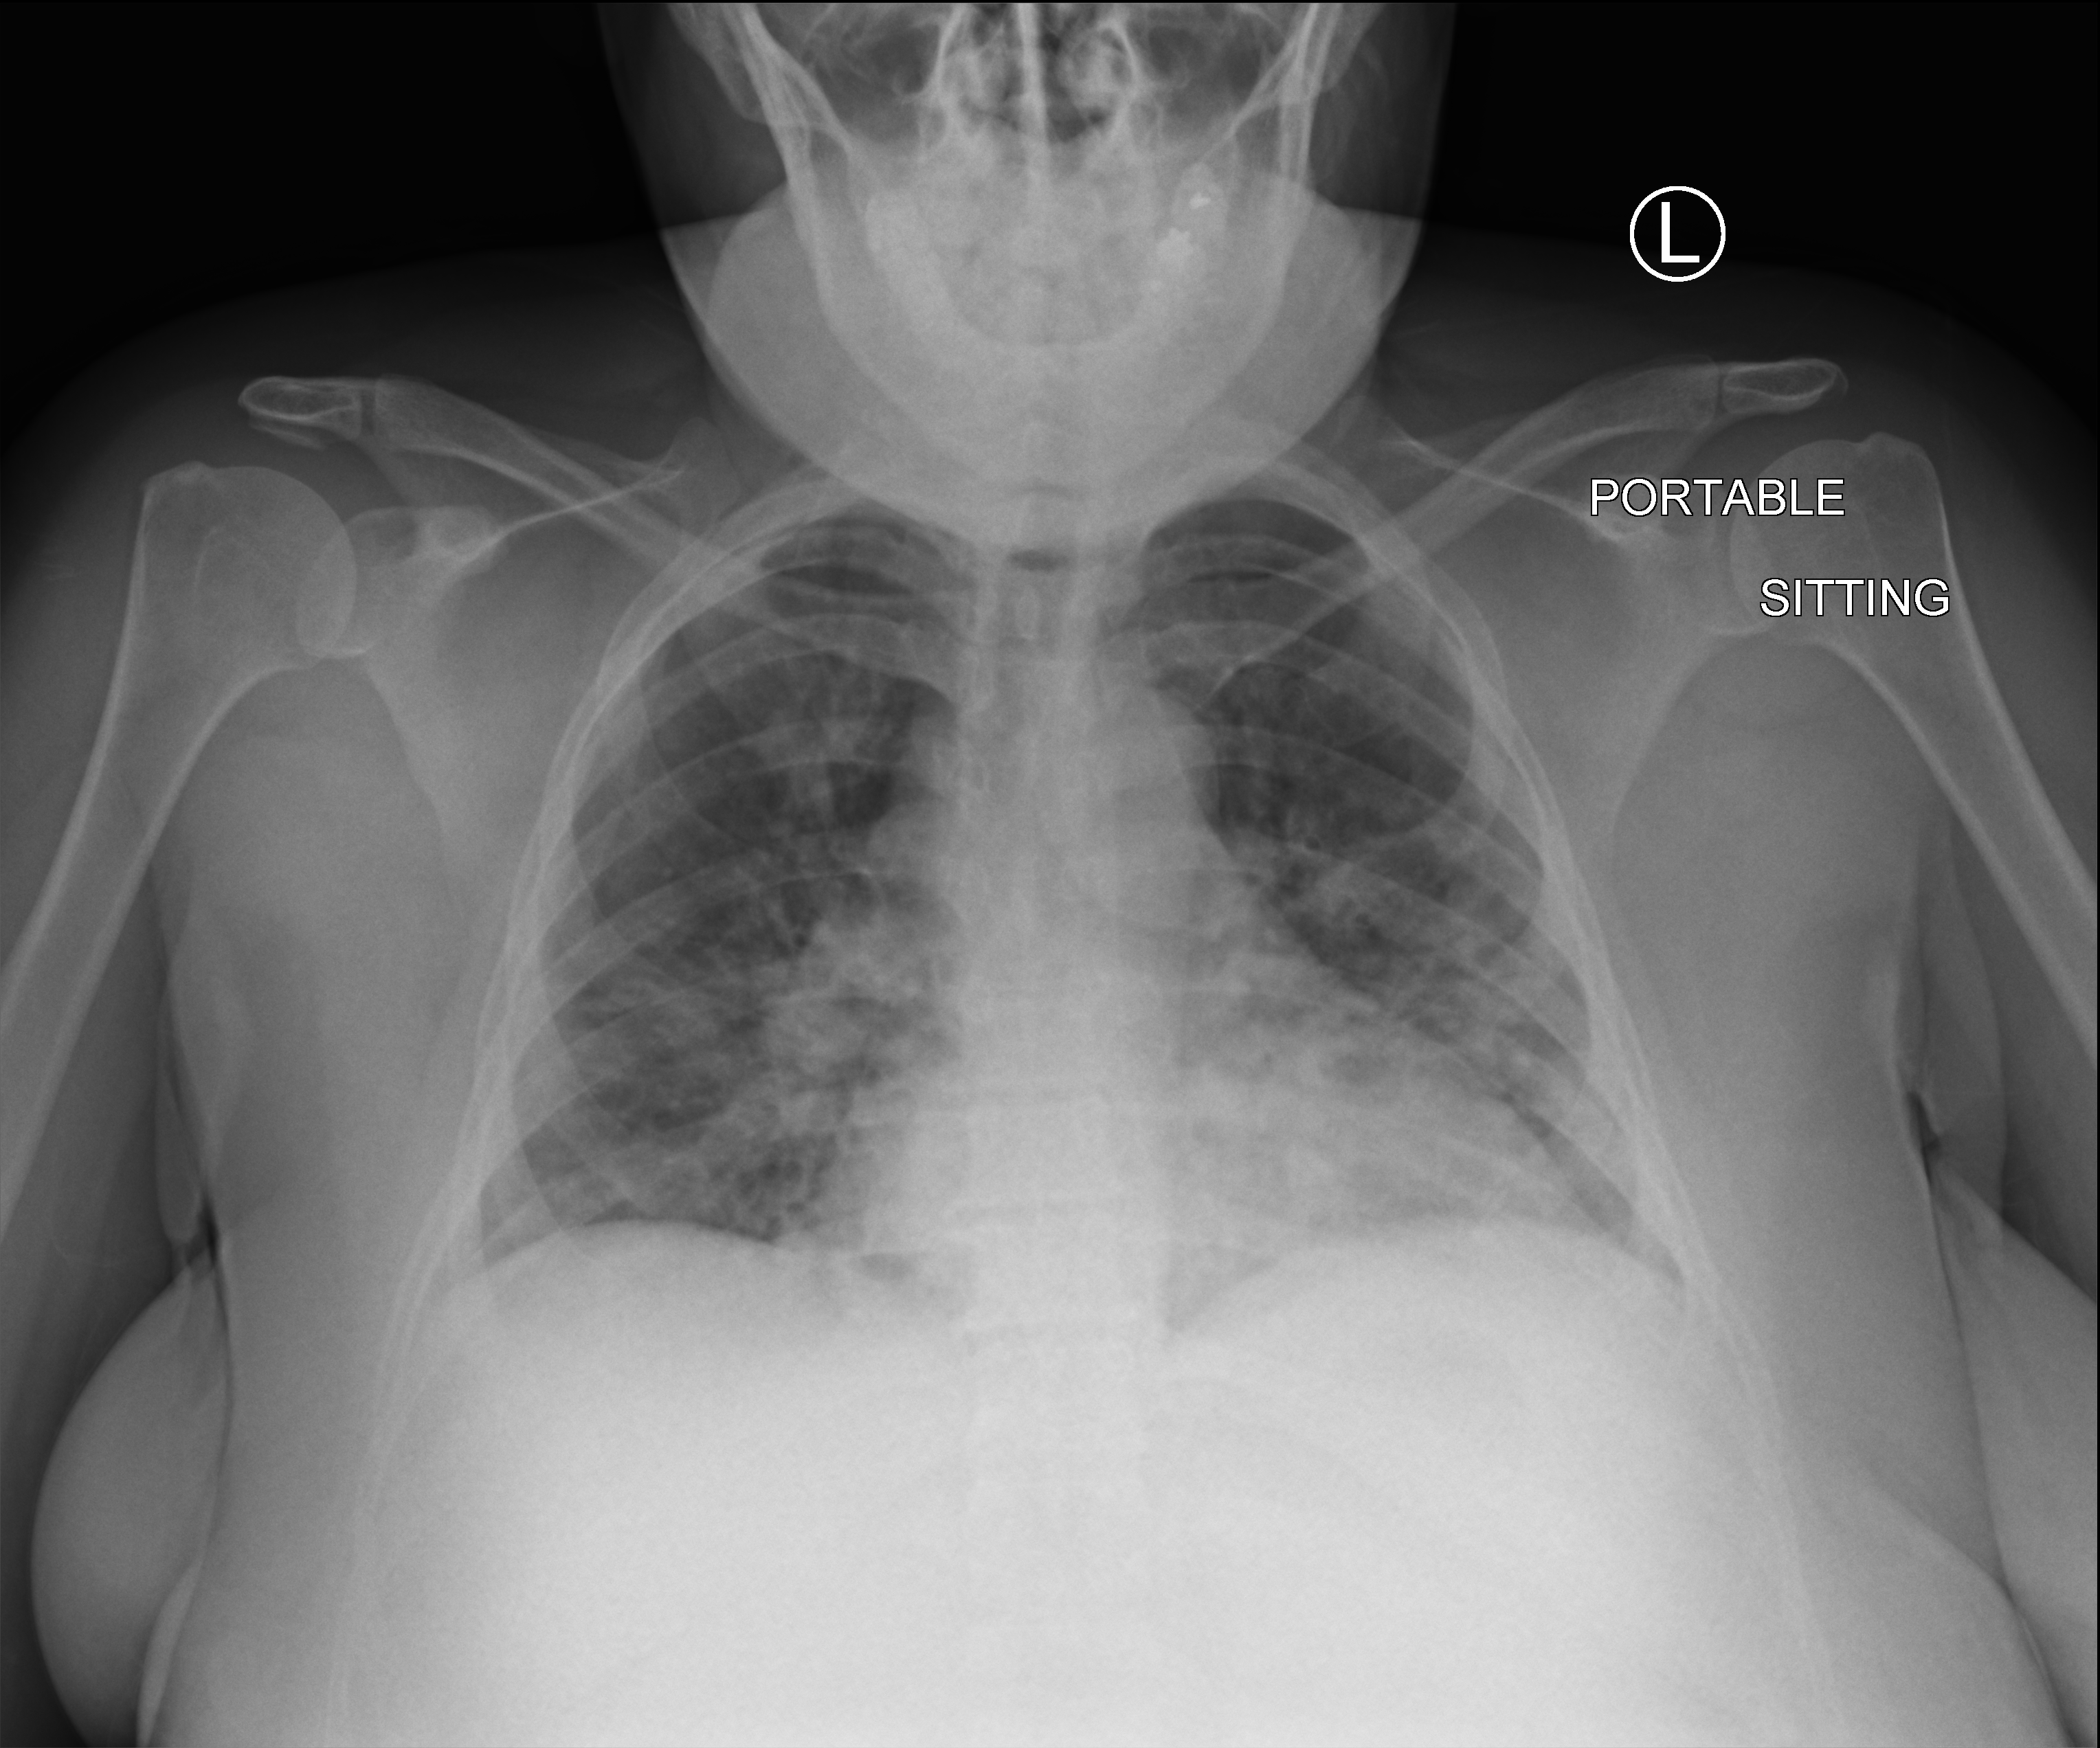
Chest X-ray, frontal view.
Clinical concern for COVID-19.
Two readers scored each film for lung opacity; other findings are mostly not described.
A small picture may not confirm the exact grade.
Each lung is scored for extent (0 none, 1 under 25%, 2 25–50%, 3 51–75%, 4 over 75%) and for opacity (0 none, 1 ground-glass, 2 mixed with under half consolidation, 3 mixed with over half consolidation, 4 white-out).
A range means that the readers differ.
Right lung extent 3, opacity 1; left lung extent 3, opacity 2. Mean totals: extent 6 of 8, opacity 3 of 8.